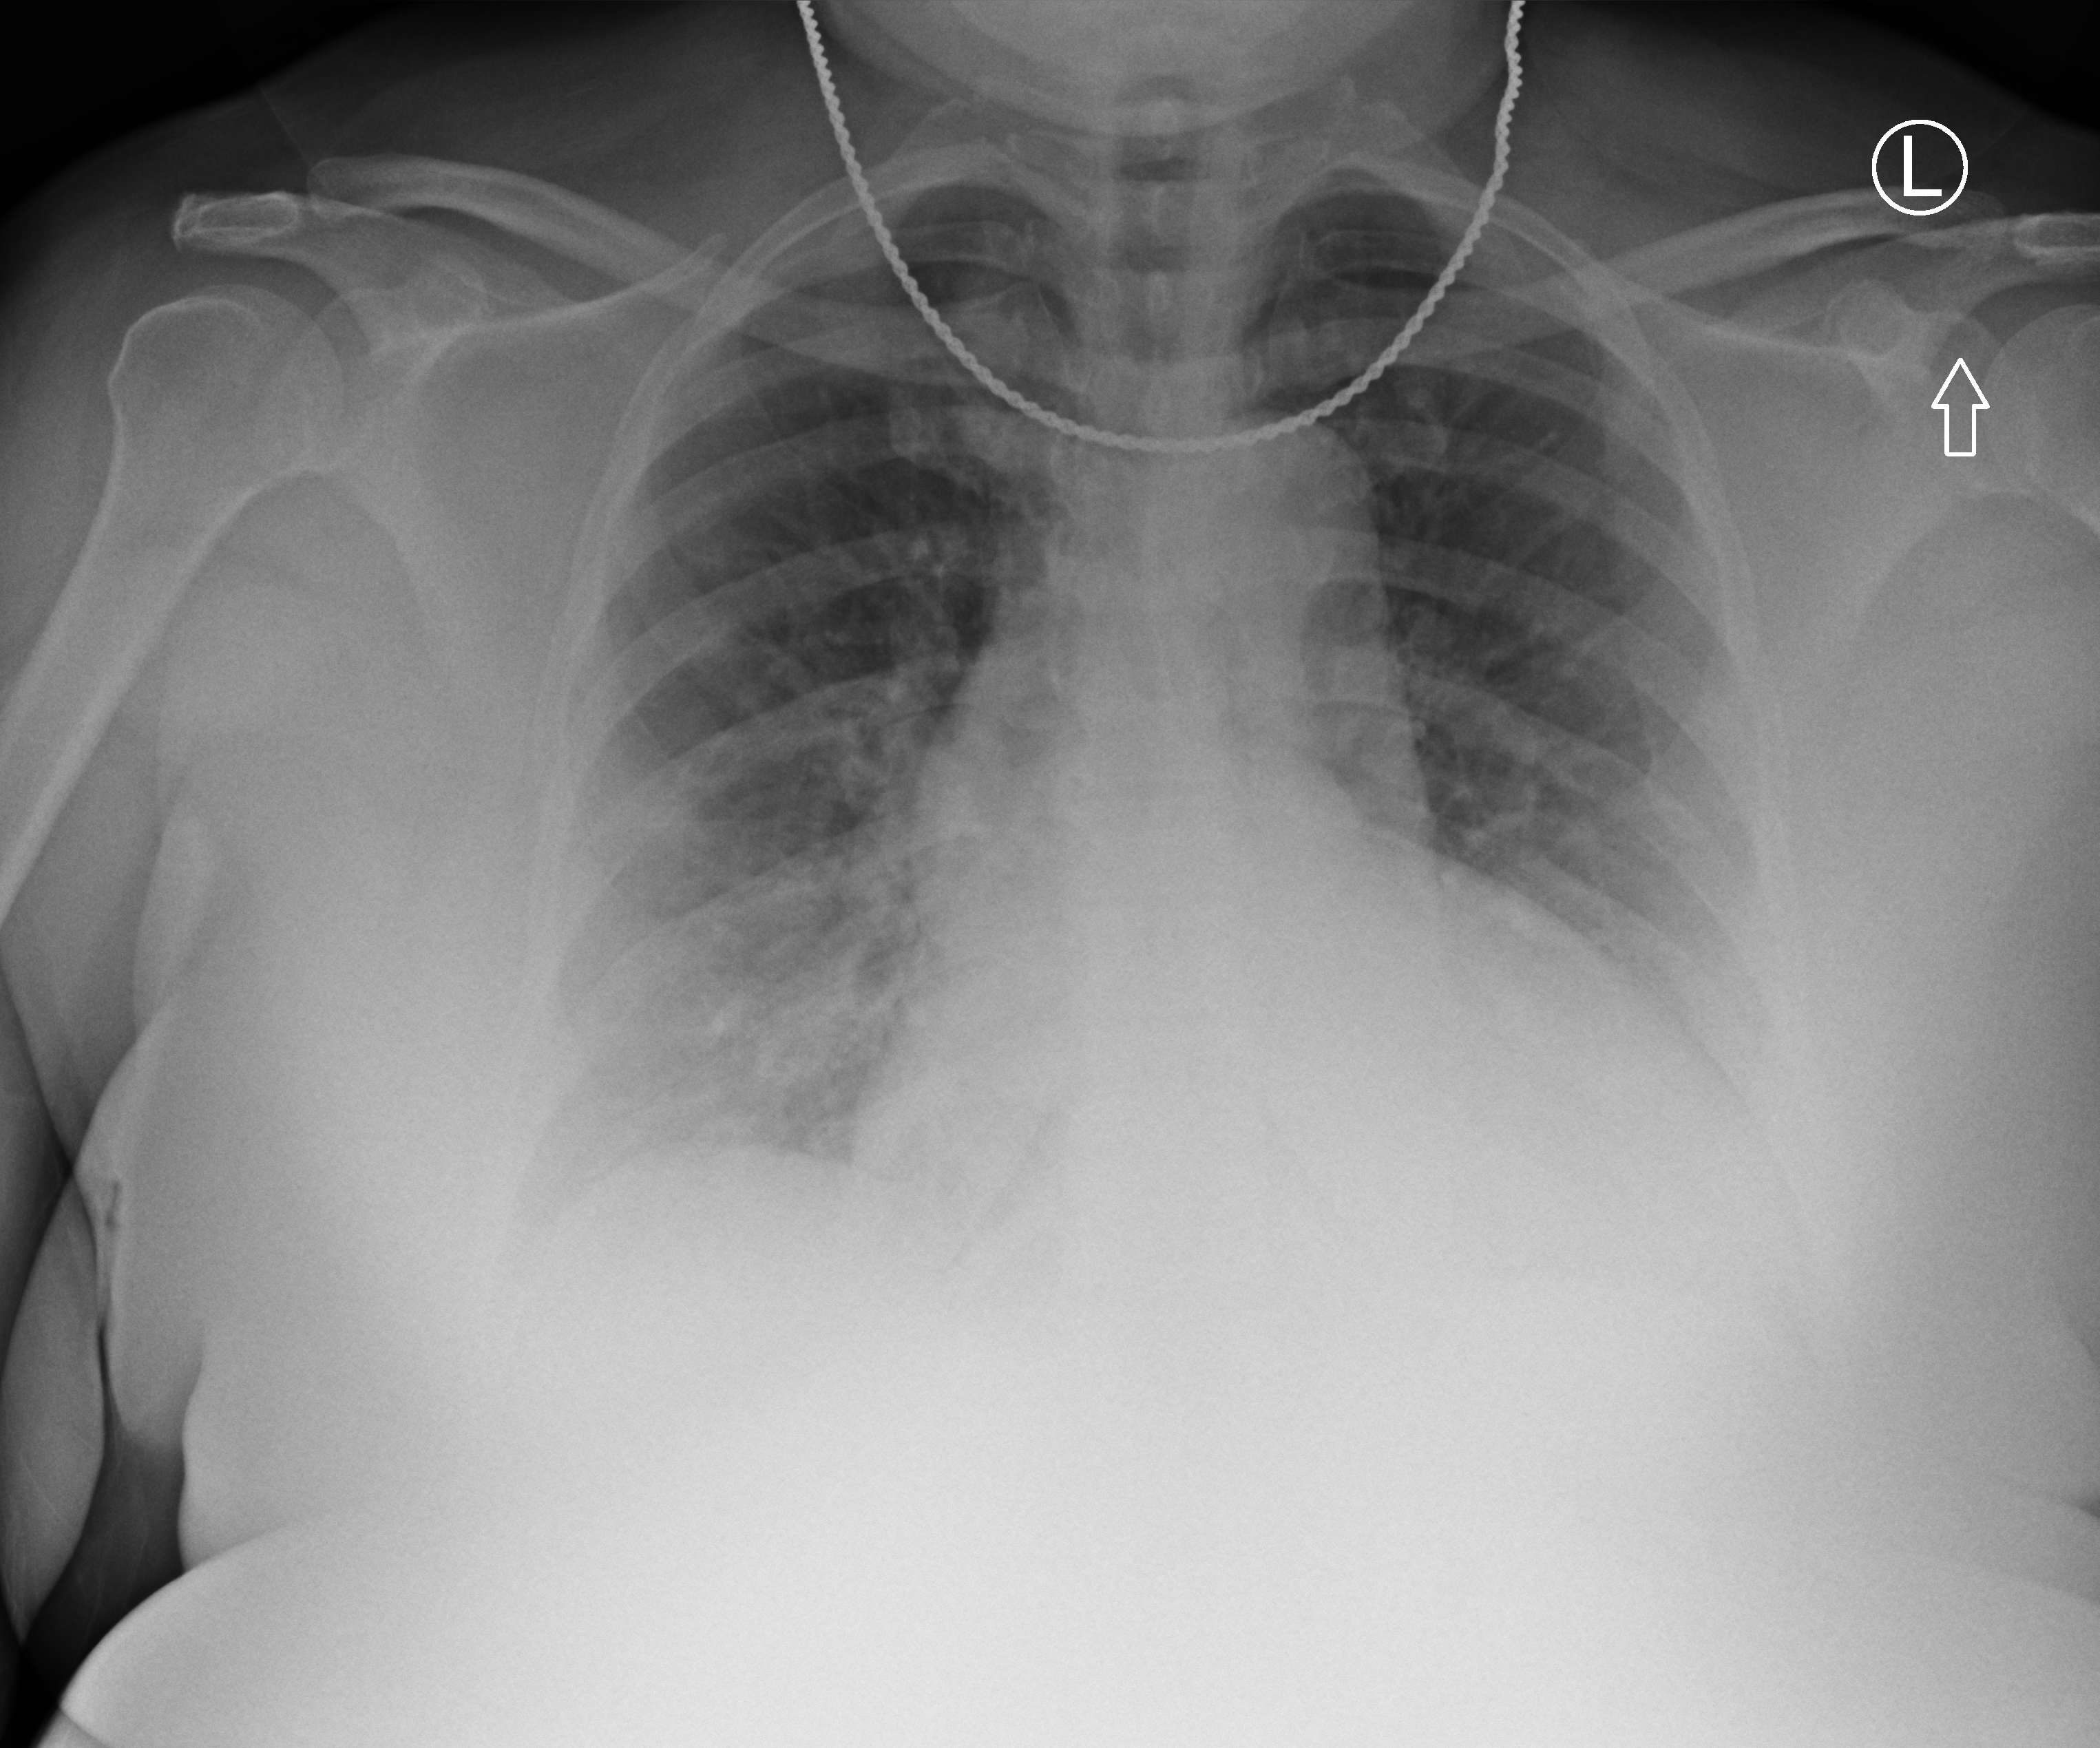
Frontal chest film.
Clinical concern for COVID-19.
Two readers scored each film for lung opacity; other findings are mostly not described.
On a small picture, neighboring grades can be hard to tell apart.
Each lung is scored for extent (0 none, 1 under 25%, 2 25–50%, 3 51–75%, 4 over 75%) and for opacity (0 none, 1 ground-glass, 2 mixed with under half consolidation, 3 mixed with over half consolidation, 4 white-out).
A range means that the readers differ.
Right lung extent 1–2, opacity 1–2; left lung extent 1, opacity 1–2. Mean totals: extent 2.5 of 8, opacity 3 of 8.